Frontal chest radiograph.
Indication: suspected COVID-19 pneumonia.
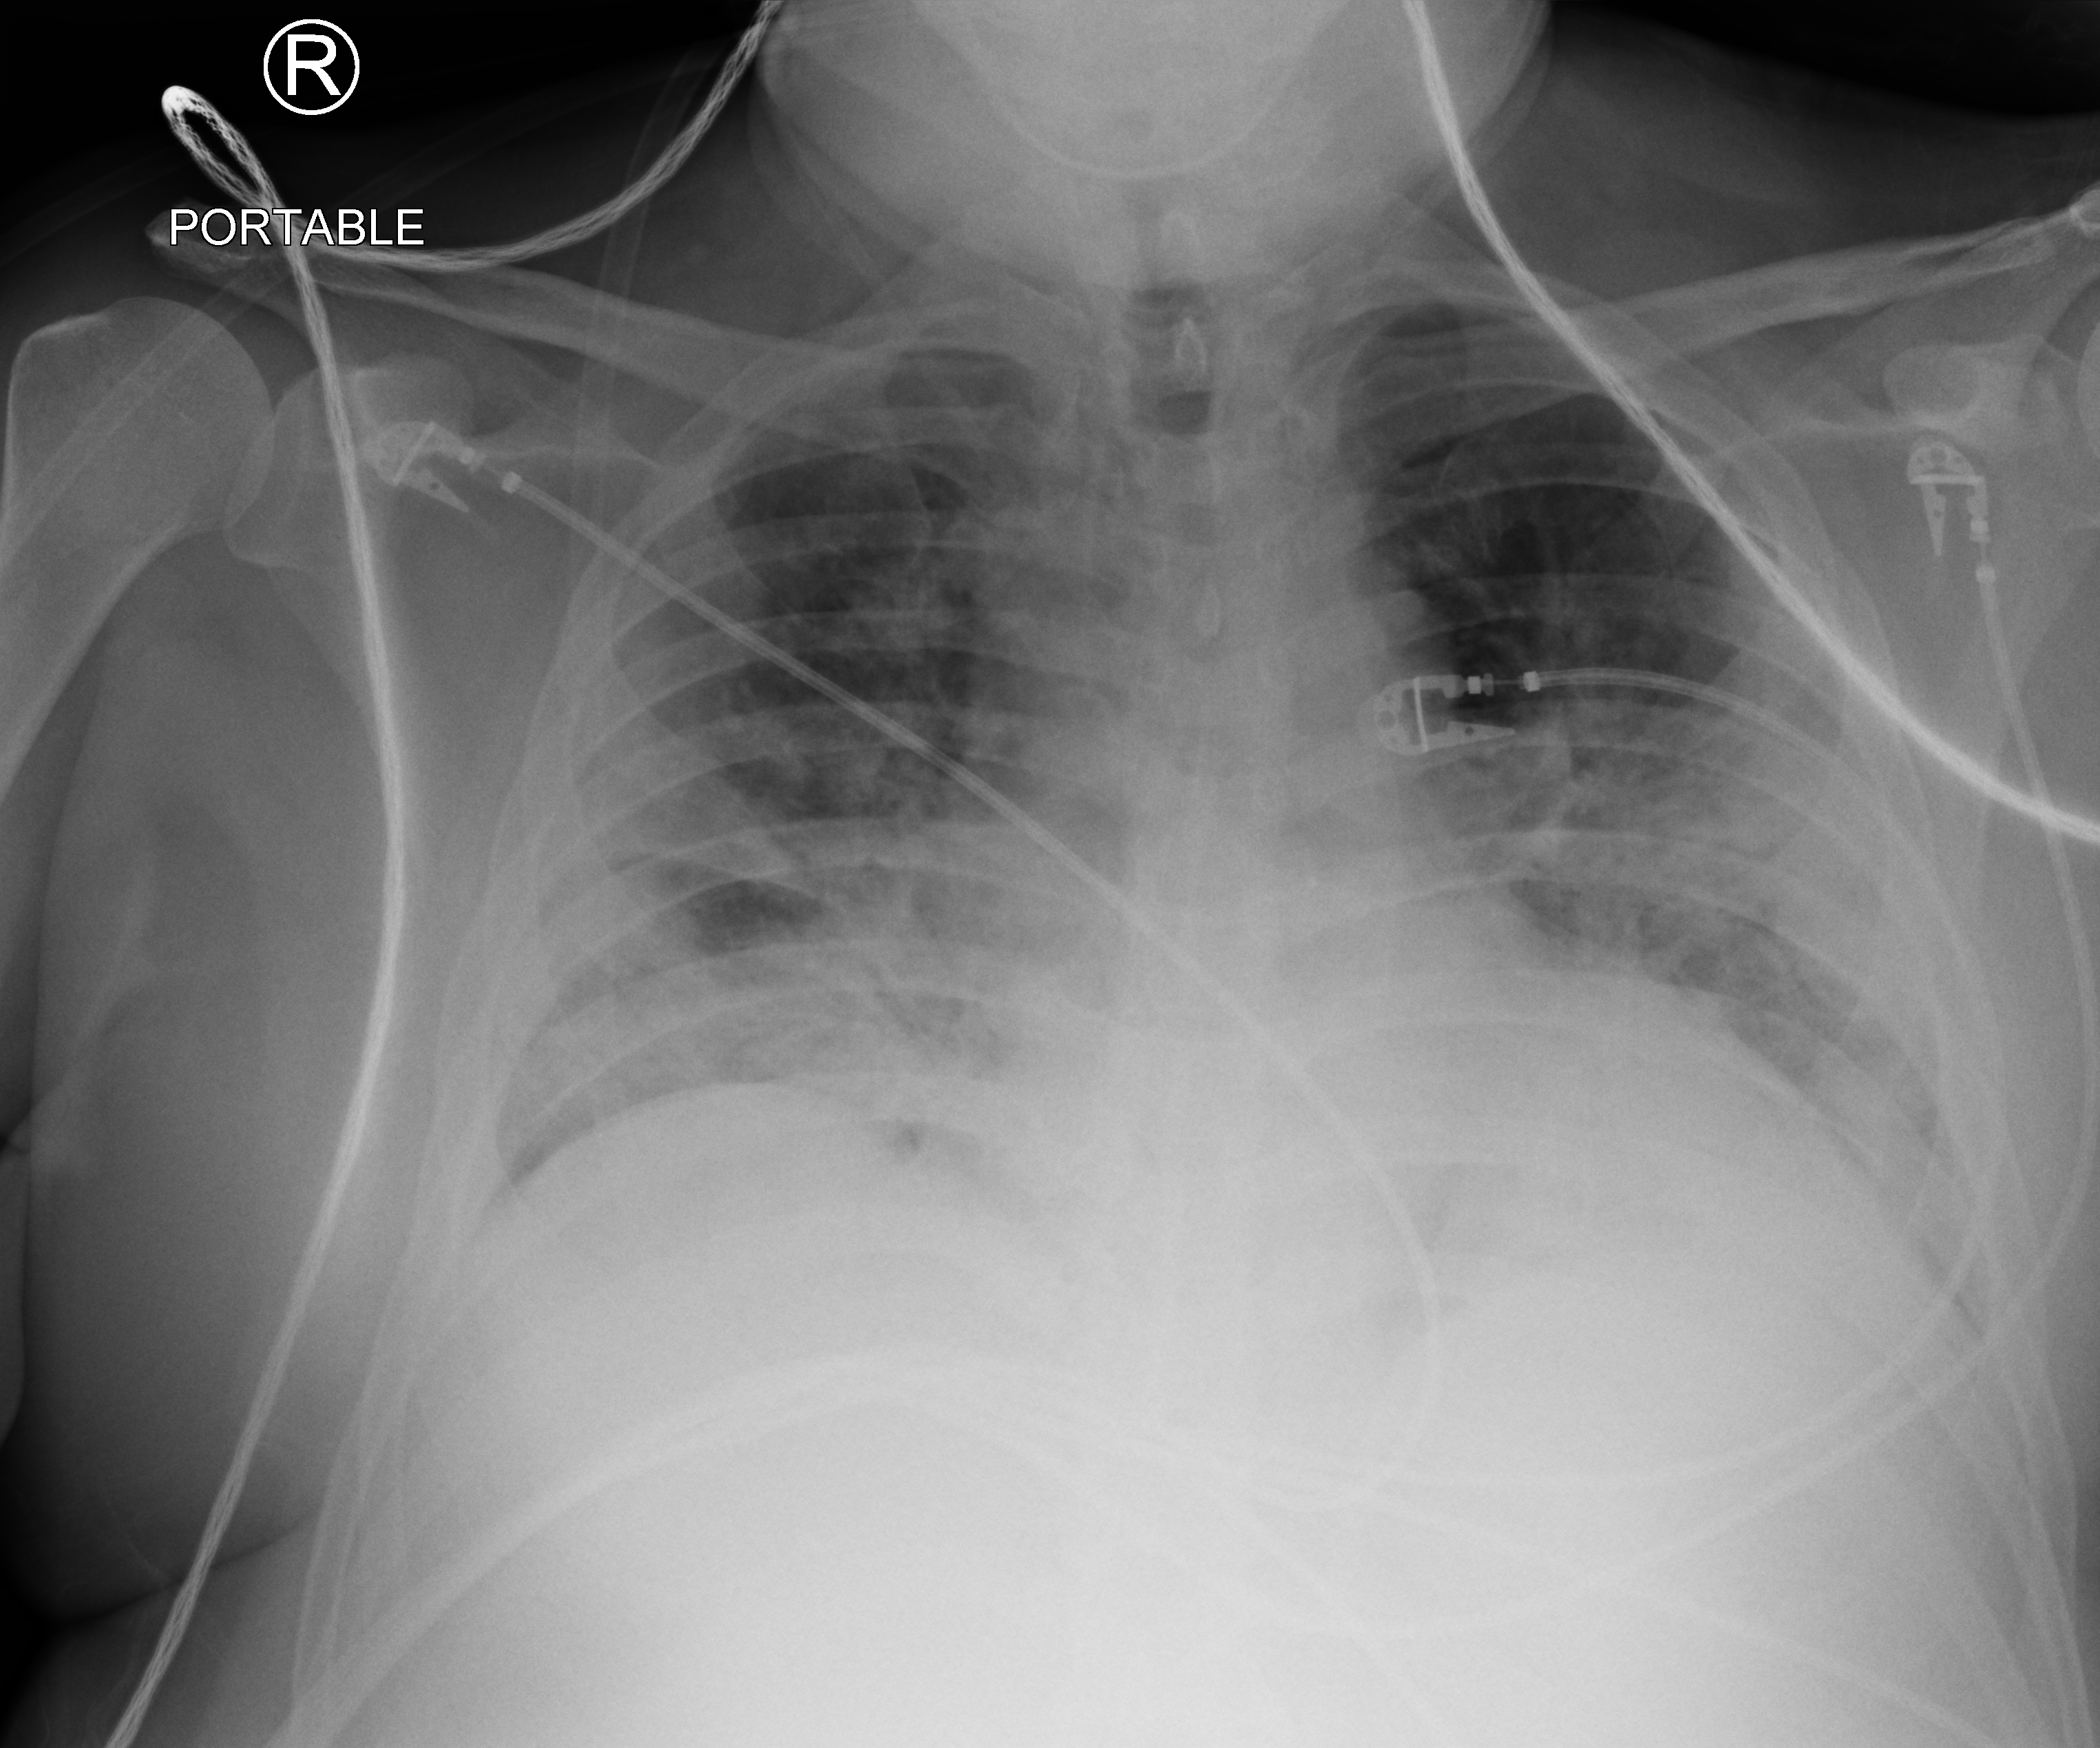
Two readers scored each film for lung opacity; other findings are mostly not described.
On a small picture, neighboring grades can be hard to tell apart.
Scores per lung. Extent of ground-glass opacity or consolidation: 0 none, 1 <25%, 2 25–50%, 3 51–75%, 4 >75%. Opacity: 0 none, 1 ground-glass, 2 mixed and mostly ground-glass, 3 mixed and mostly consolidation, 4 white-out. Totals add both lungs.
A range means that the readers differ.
Right lung extent 3–4, opacity 3; left lung extent 3, opacity 3. Mean totals: extent 6.5 of 8, opacity 6 of 8.